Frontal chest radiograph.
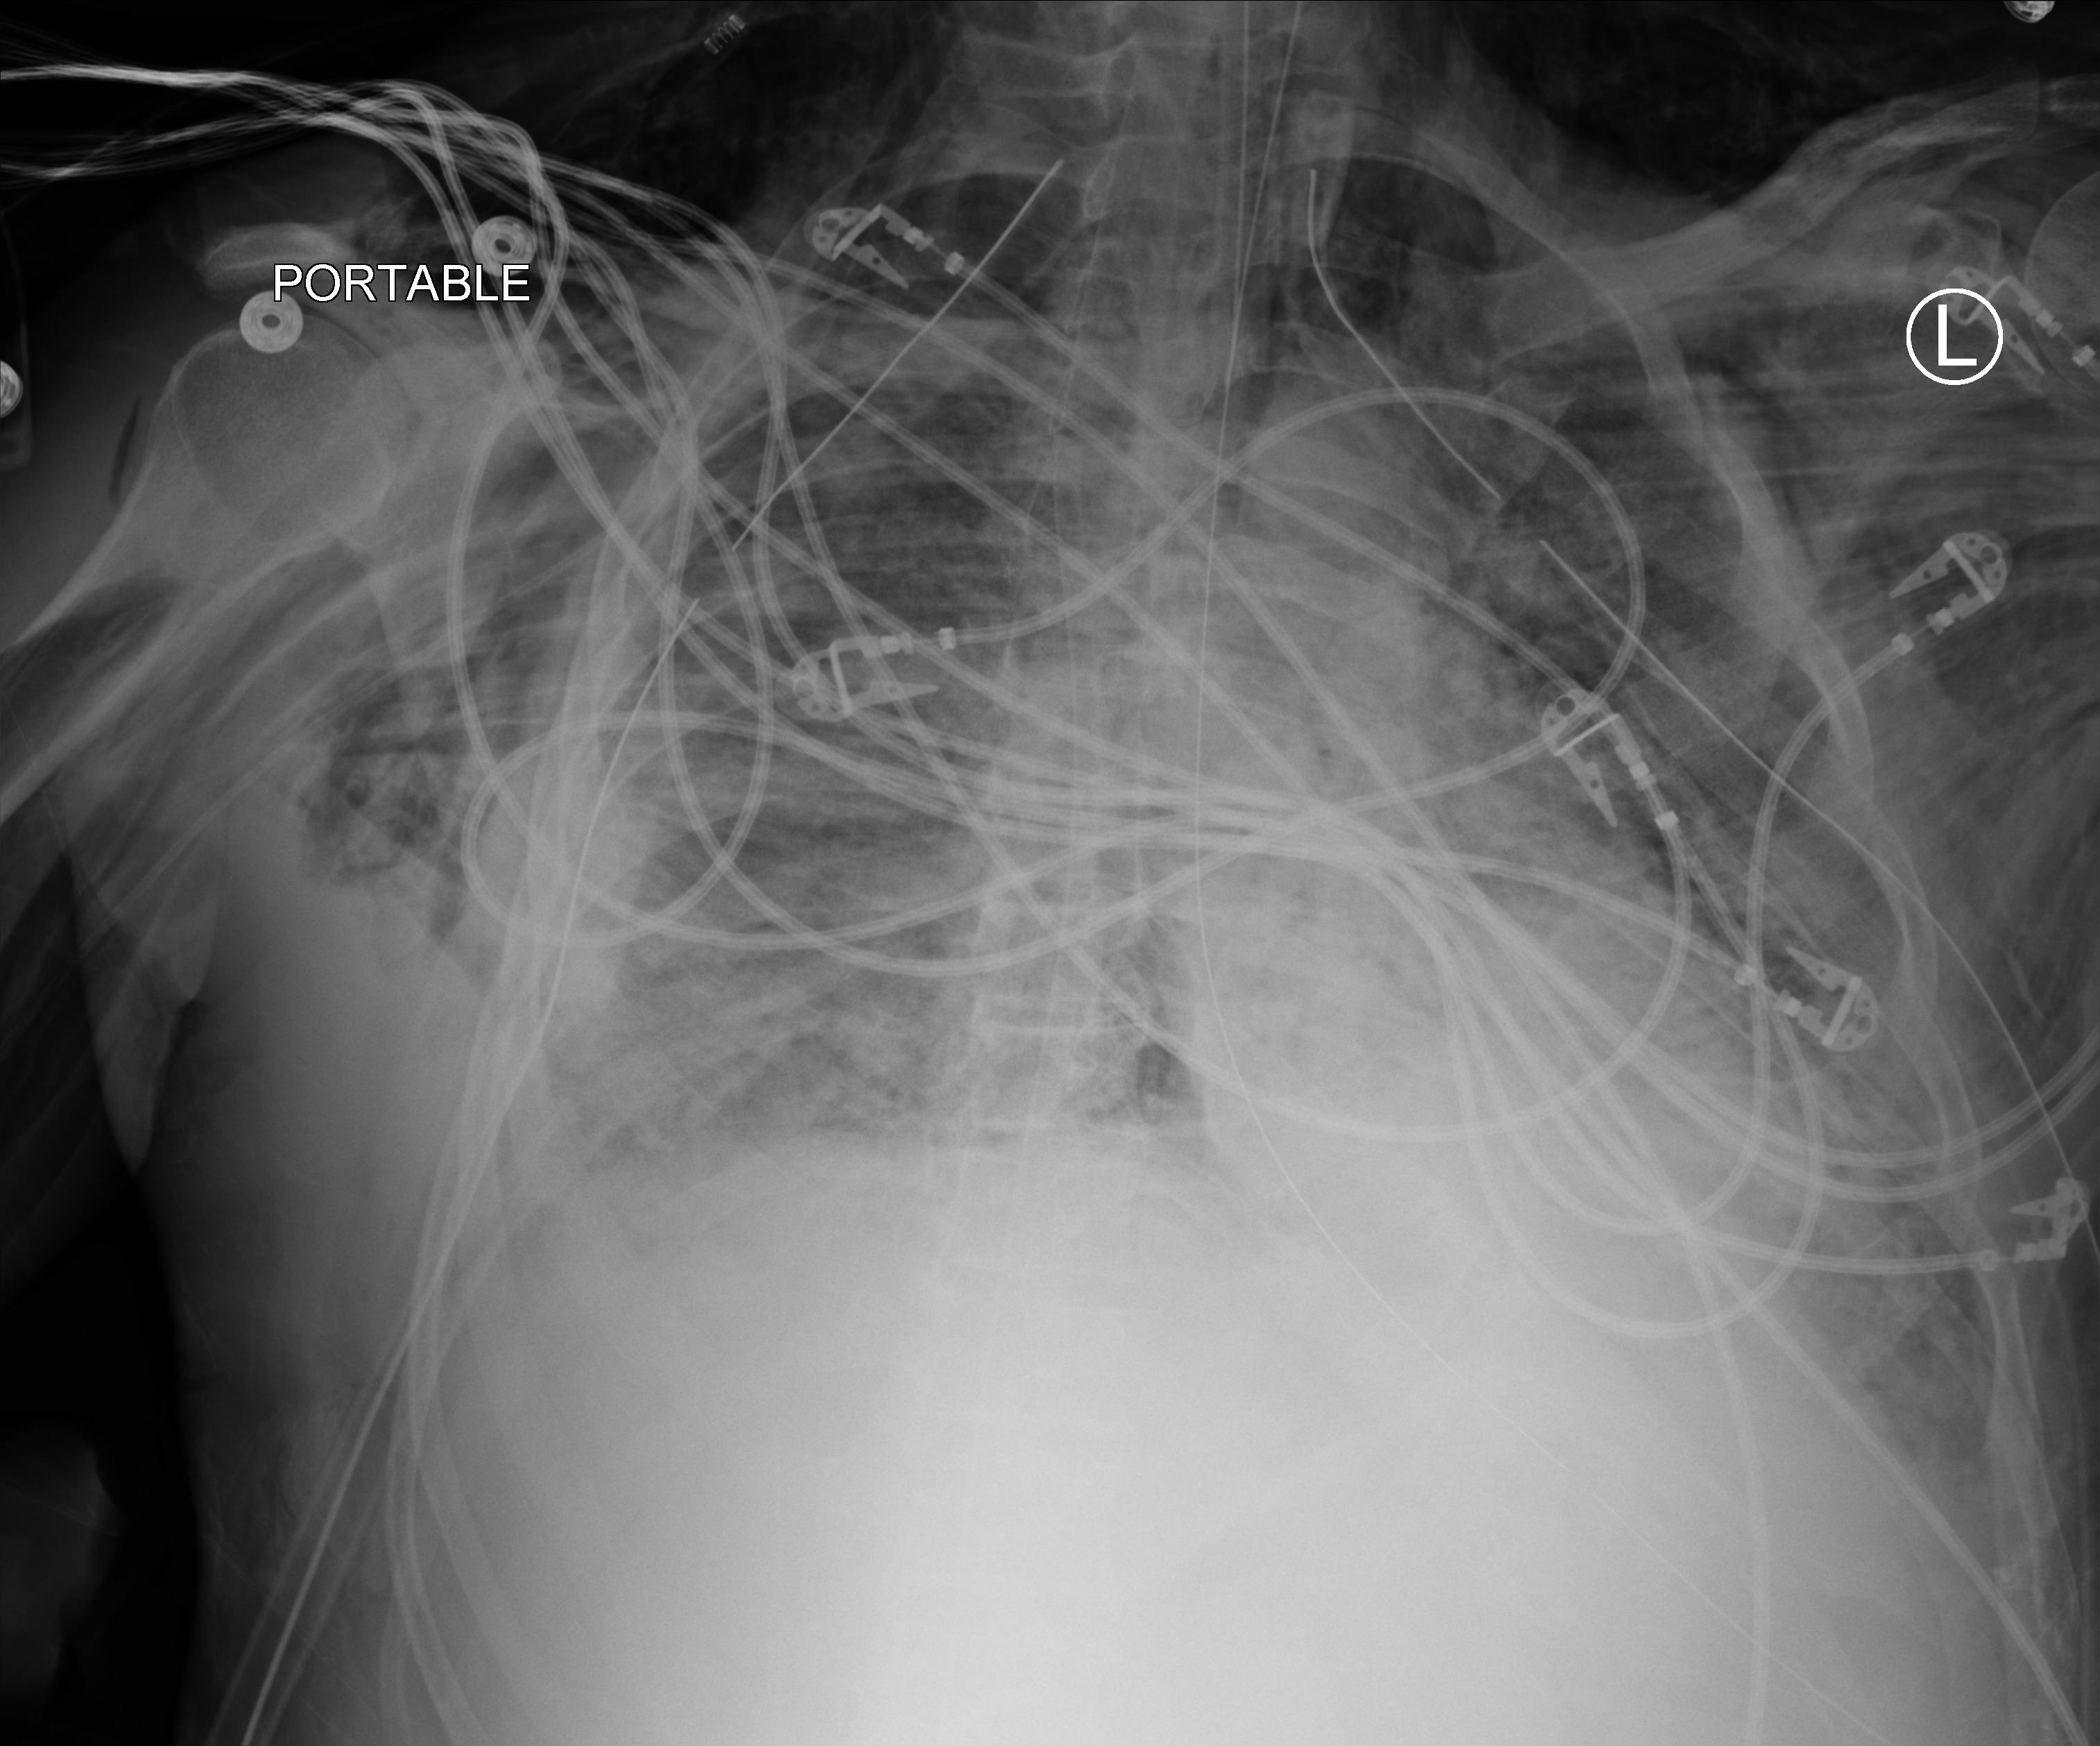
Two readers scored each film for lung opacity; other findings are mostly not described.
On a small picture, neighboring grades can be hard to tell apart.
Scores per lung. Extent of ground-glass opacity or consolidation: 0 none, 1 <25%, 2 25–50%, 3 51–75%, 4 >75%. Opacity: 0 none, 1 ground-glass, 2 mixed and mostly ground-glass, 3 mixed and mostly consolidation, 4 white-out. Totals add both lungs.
Reader 1: extent right 4, left 4 (total 8); opacity right 4, left 4 (total 8).
Reader 2: extent right 4, left 4 (total 8); opacity right 3, left 3 (total 6).